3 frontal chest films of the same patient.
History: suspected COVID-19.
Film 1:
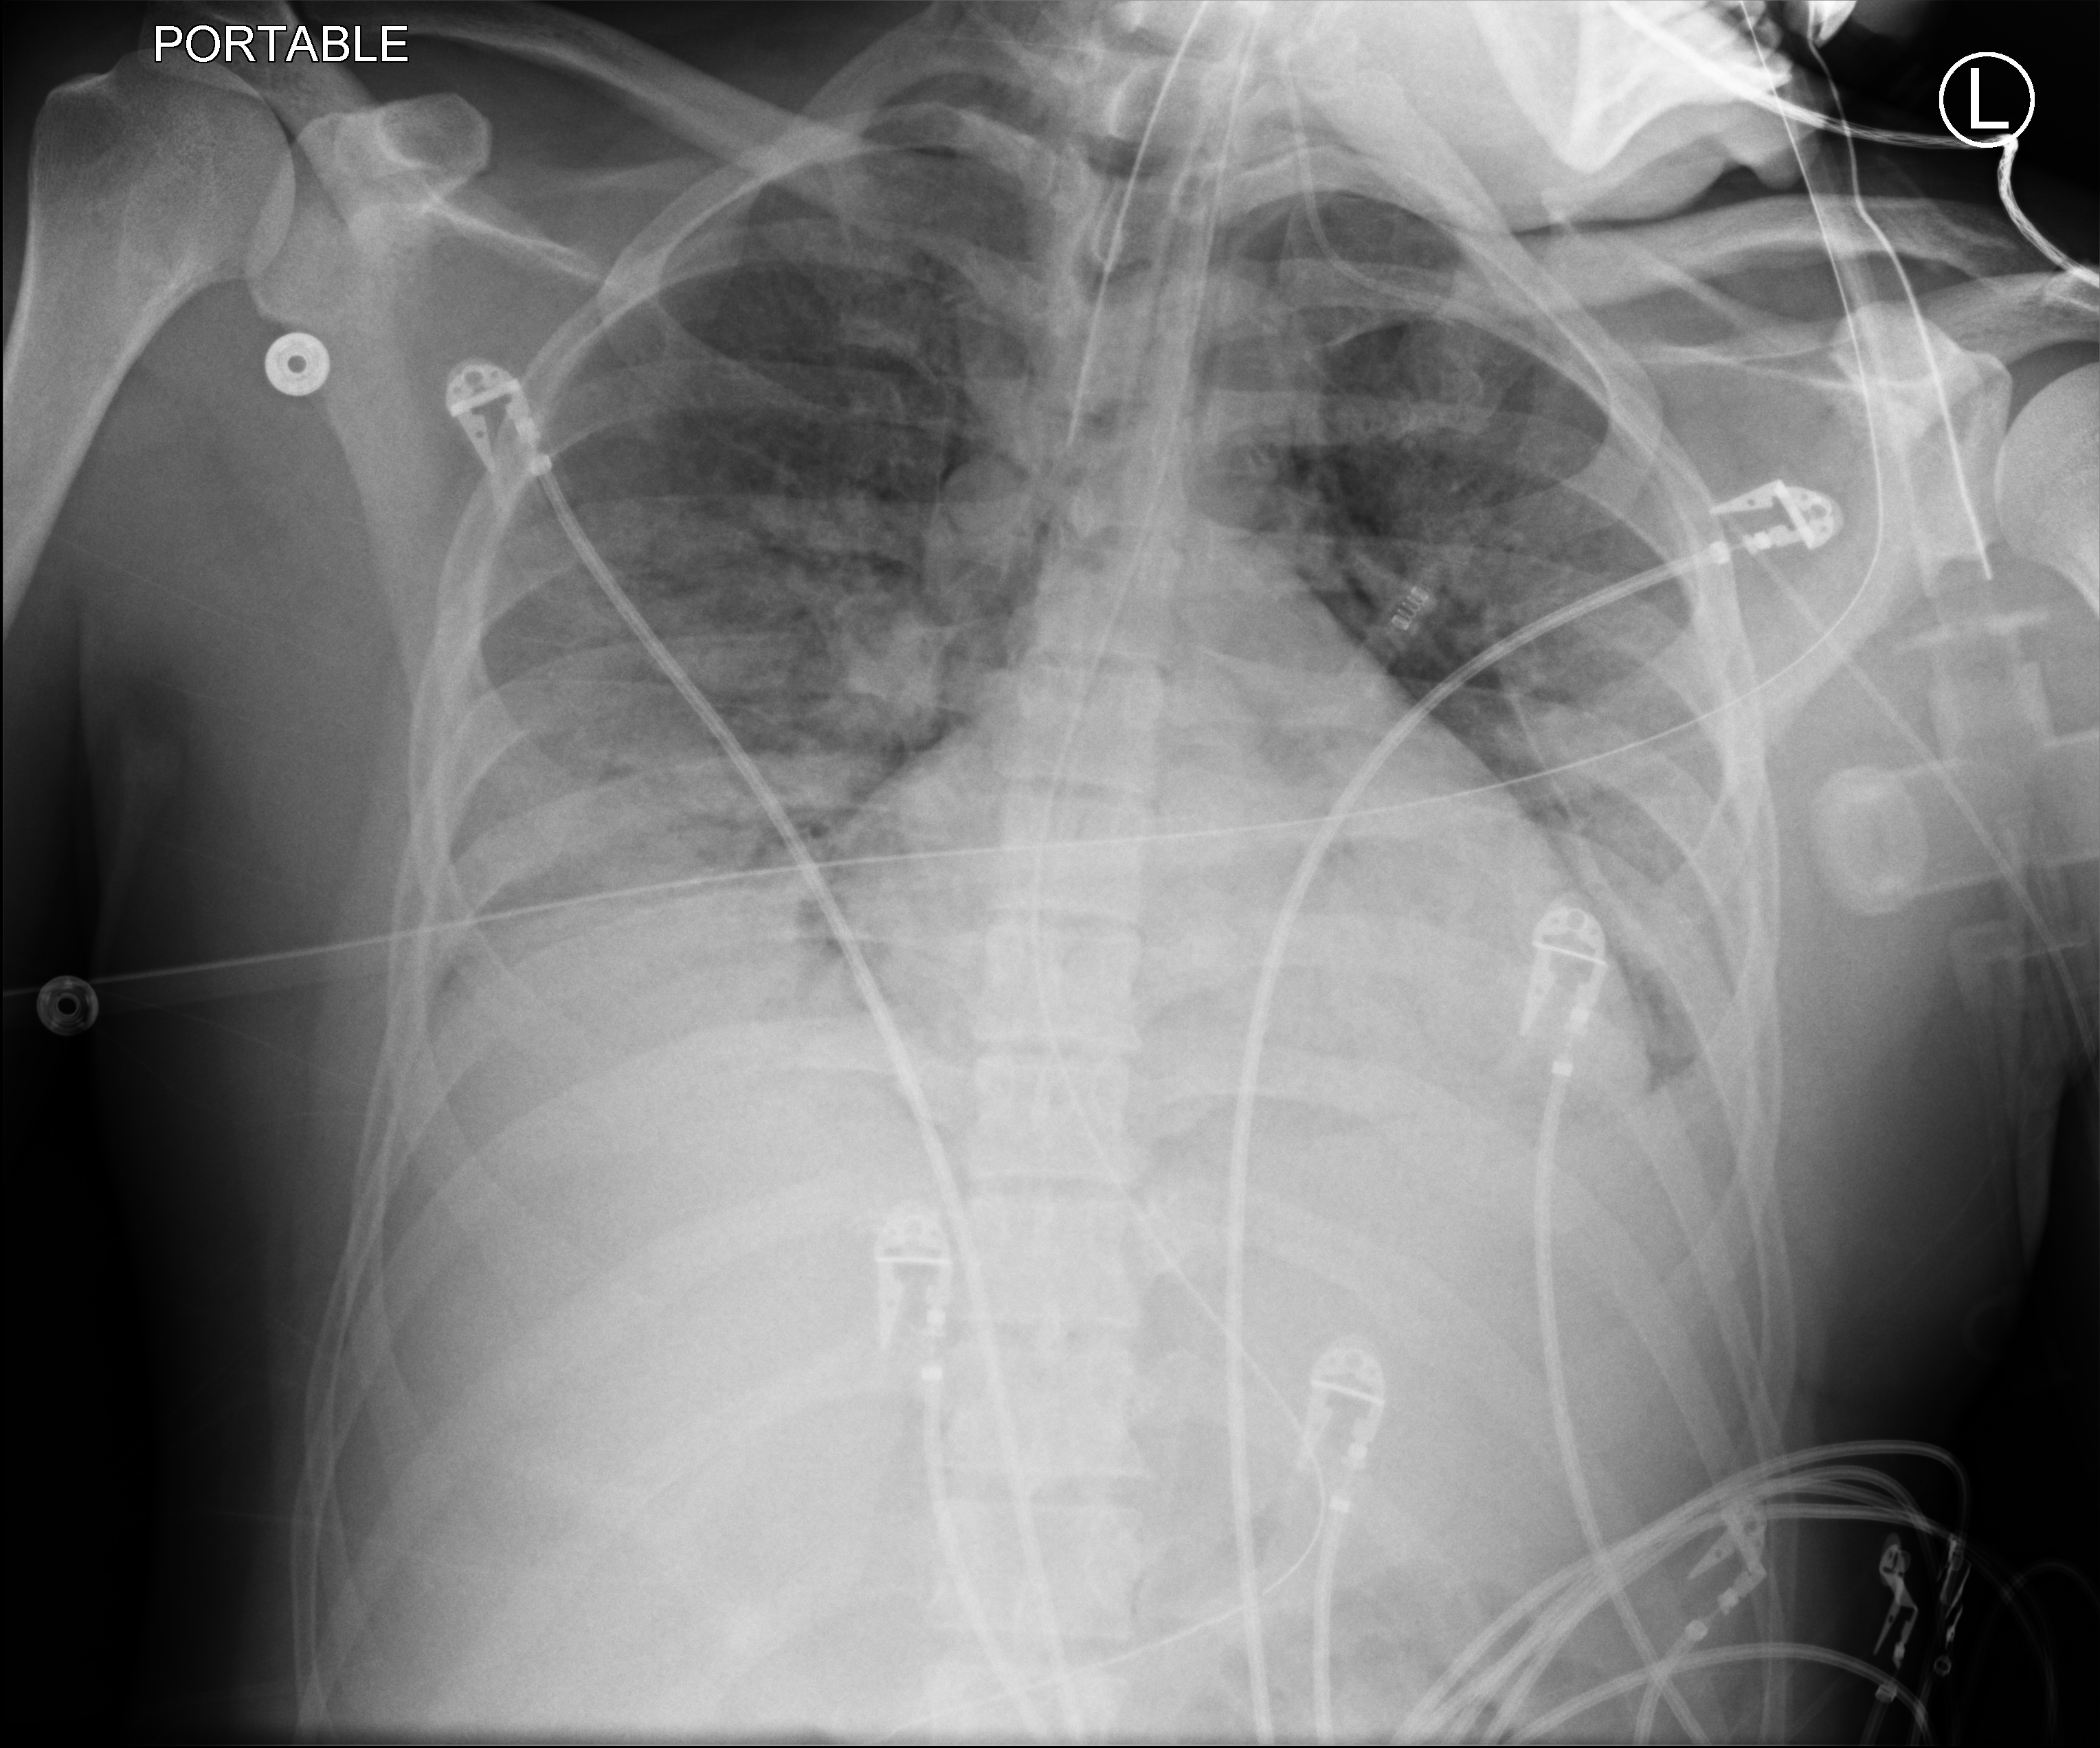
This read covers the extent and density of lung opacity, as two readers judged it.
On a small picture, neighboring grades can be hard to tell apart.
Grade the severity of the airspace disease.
Right lung: one reader saw mixed opacity, mostly consolidation, involving over 75%; the other saw mixed opacity, mostly ground-glass, involving over 75%. Left lung: one reader saw mixed opacity, mostly consolidation, involving 51–75%; the other saw mixed opacity, mostly ground-glass, involving over 75%.
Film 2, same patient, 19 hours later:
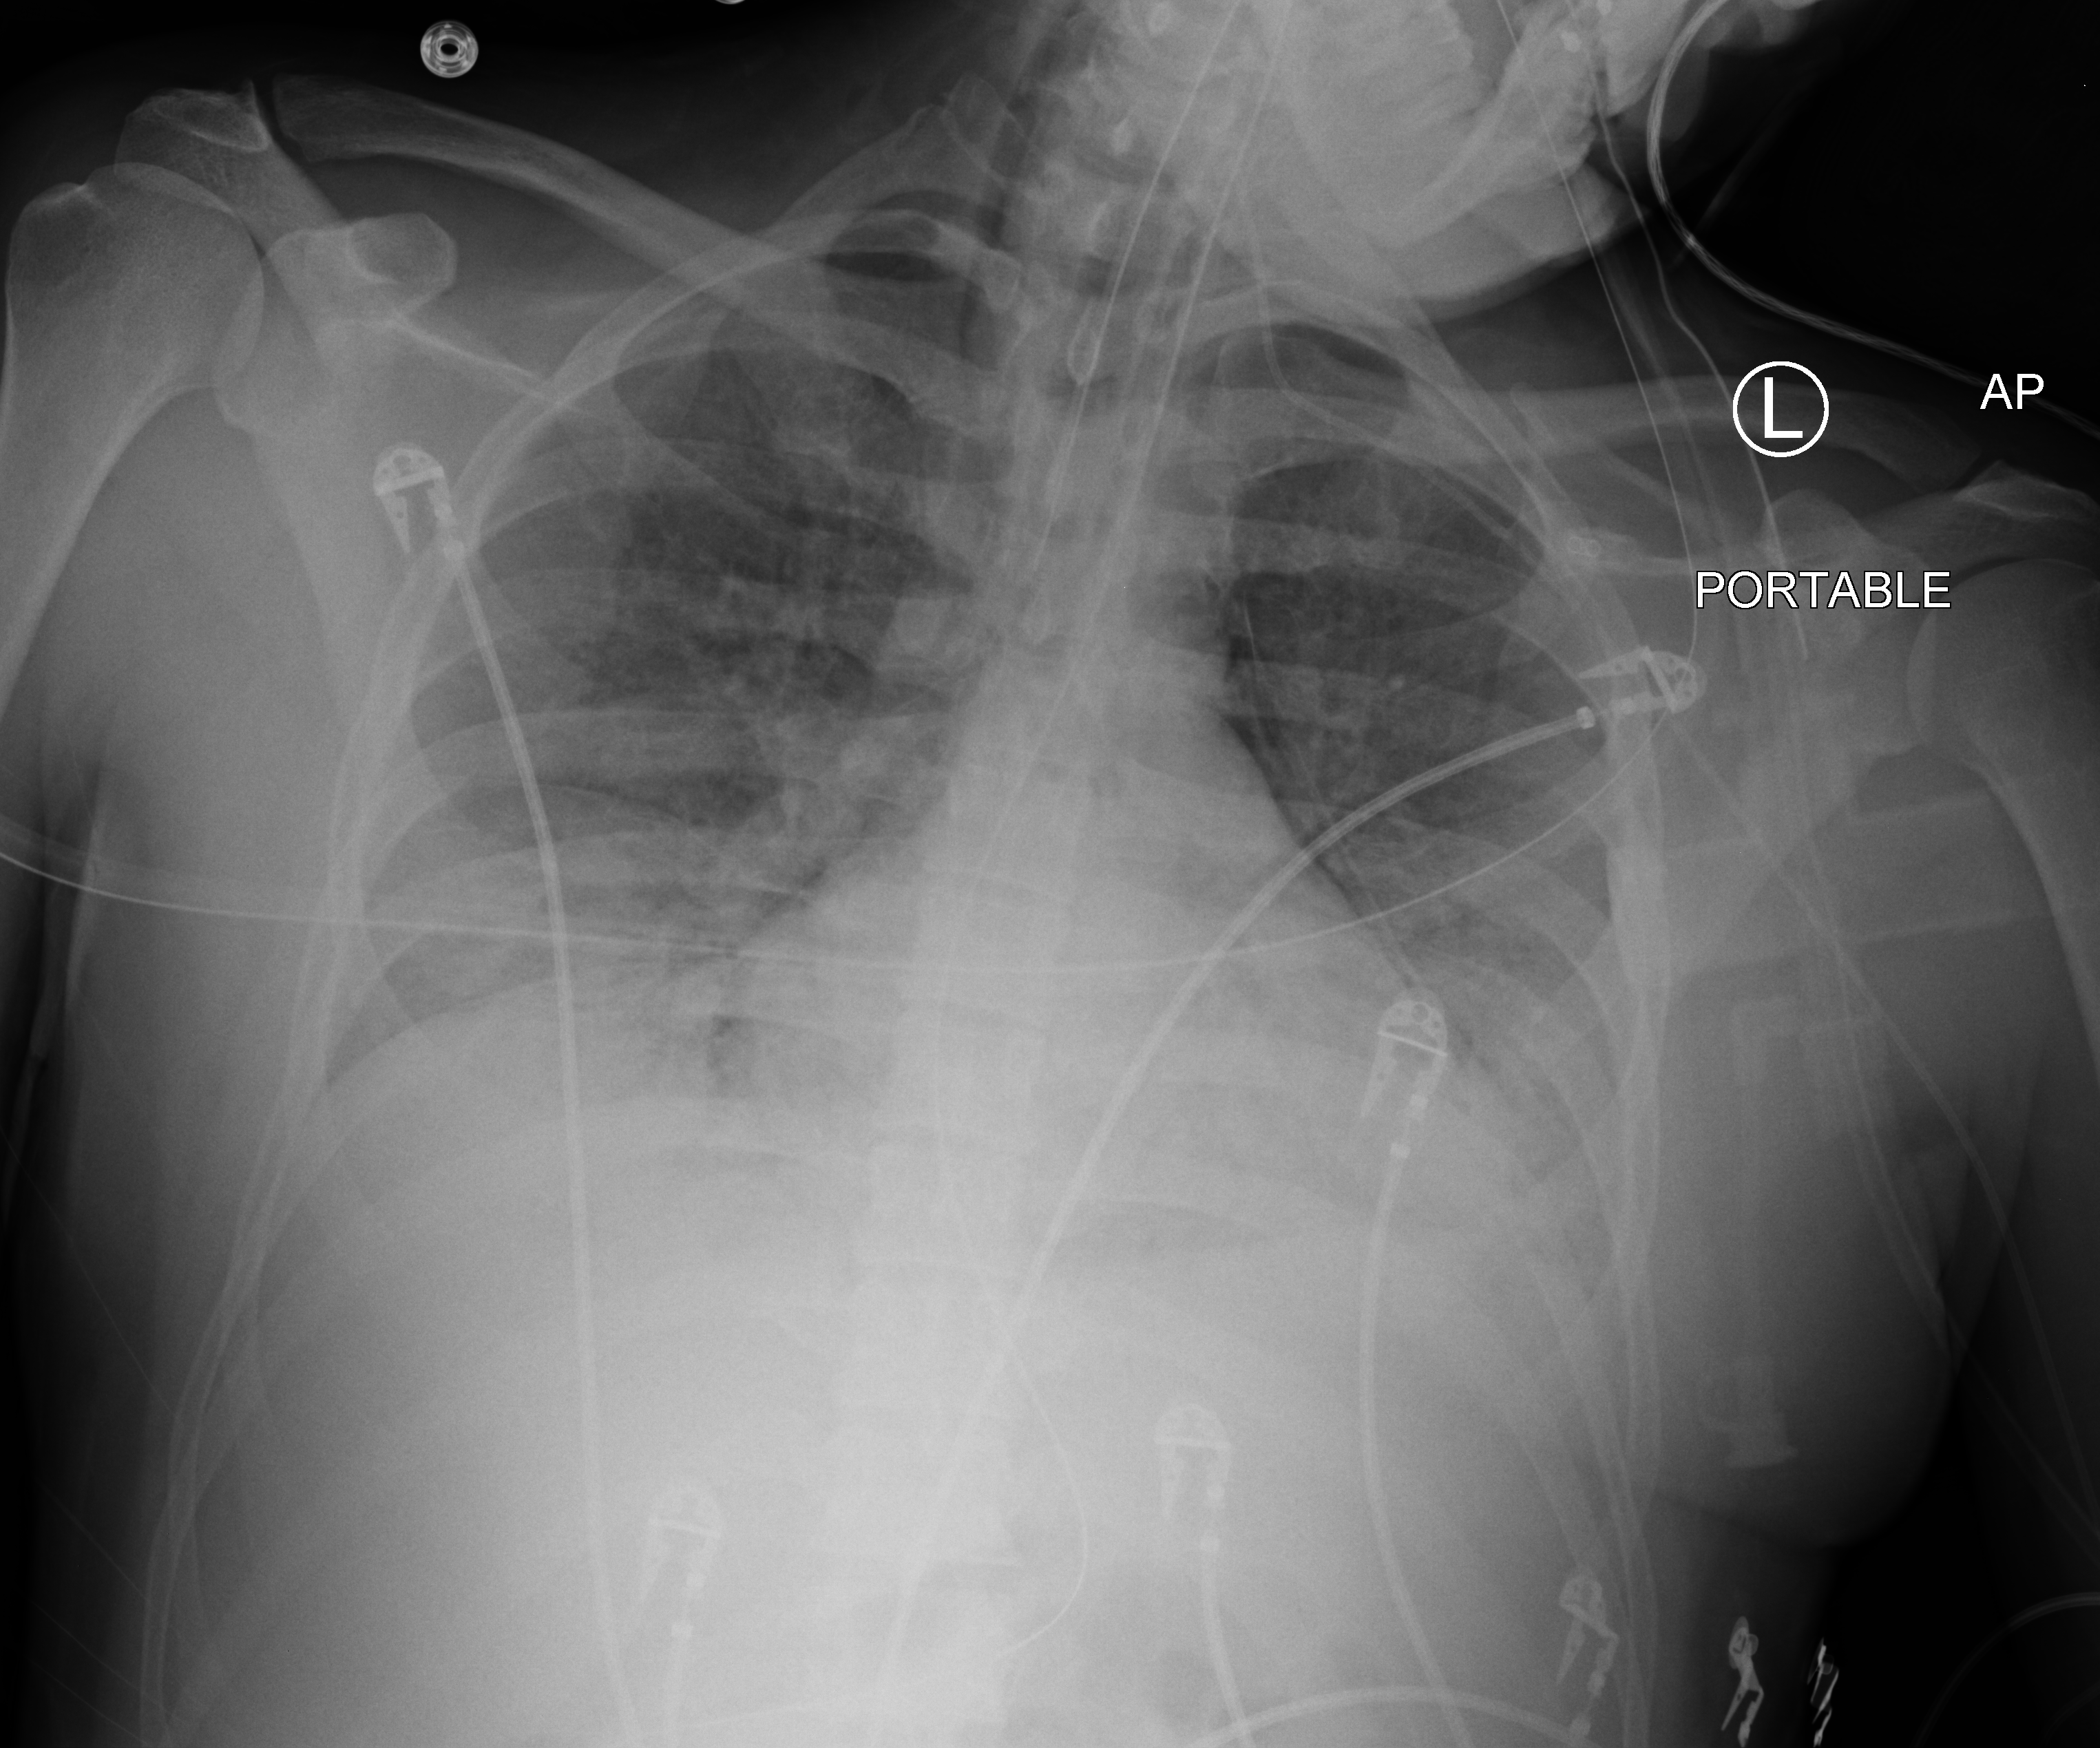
Right lung: one reader saw mixed opacity, mostly consolidation, involving over 75%; the other saw mixed opacity, mostly ground-glass, involving over 75%. Left lung: one reader saw mixed opacity, mostly consolidation, involving 51–75%; the other saw mixed opacity, mostly ground-glass, involving over 75%.
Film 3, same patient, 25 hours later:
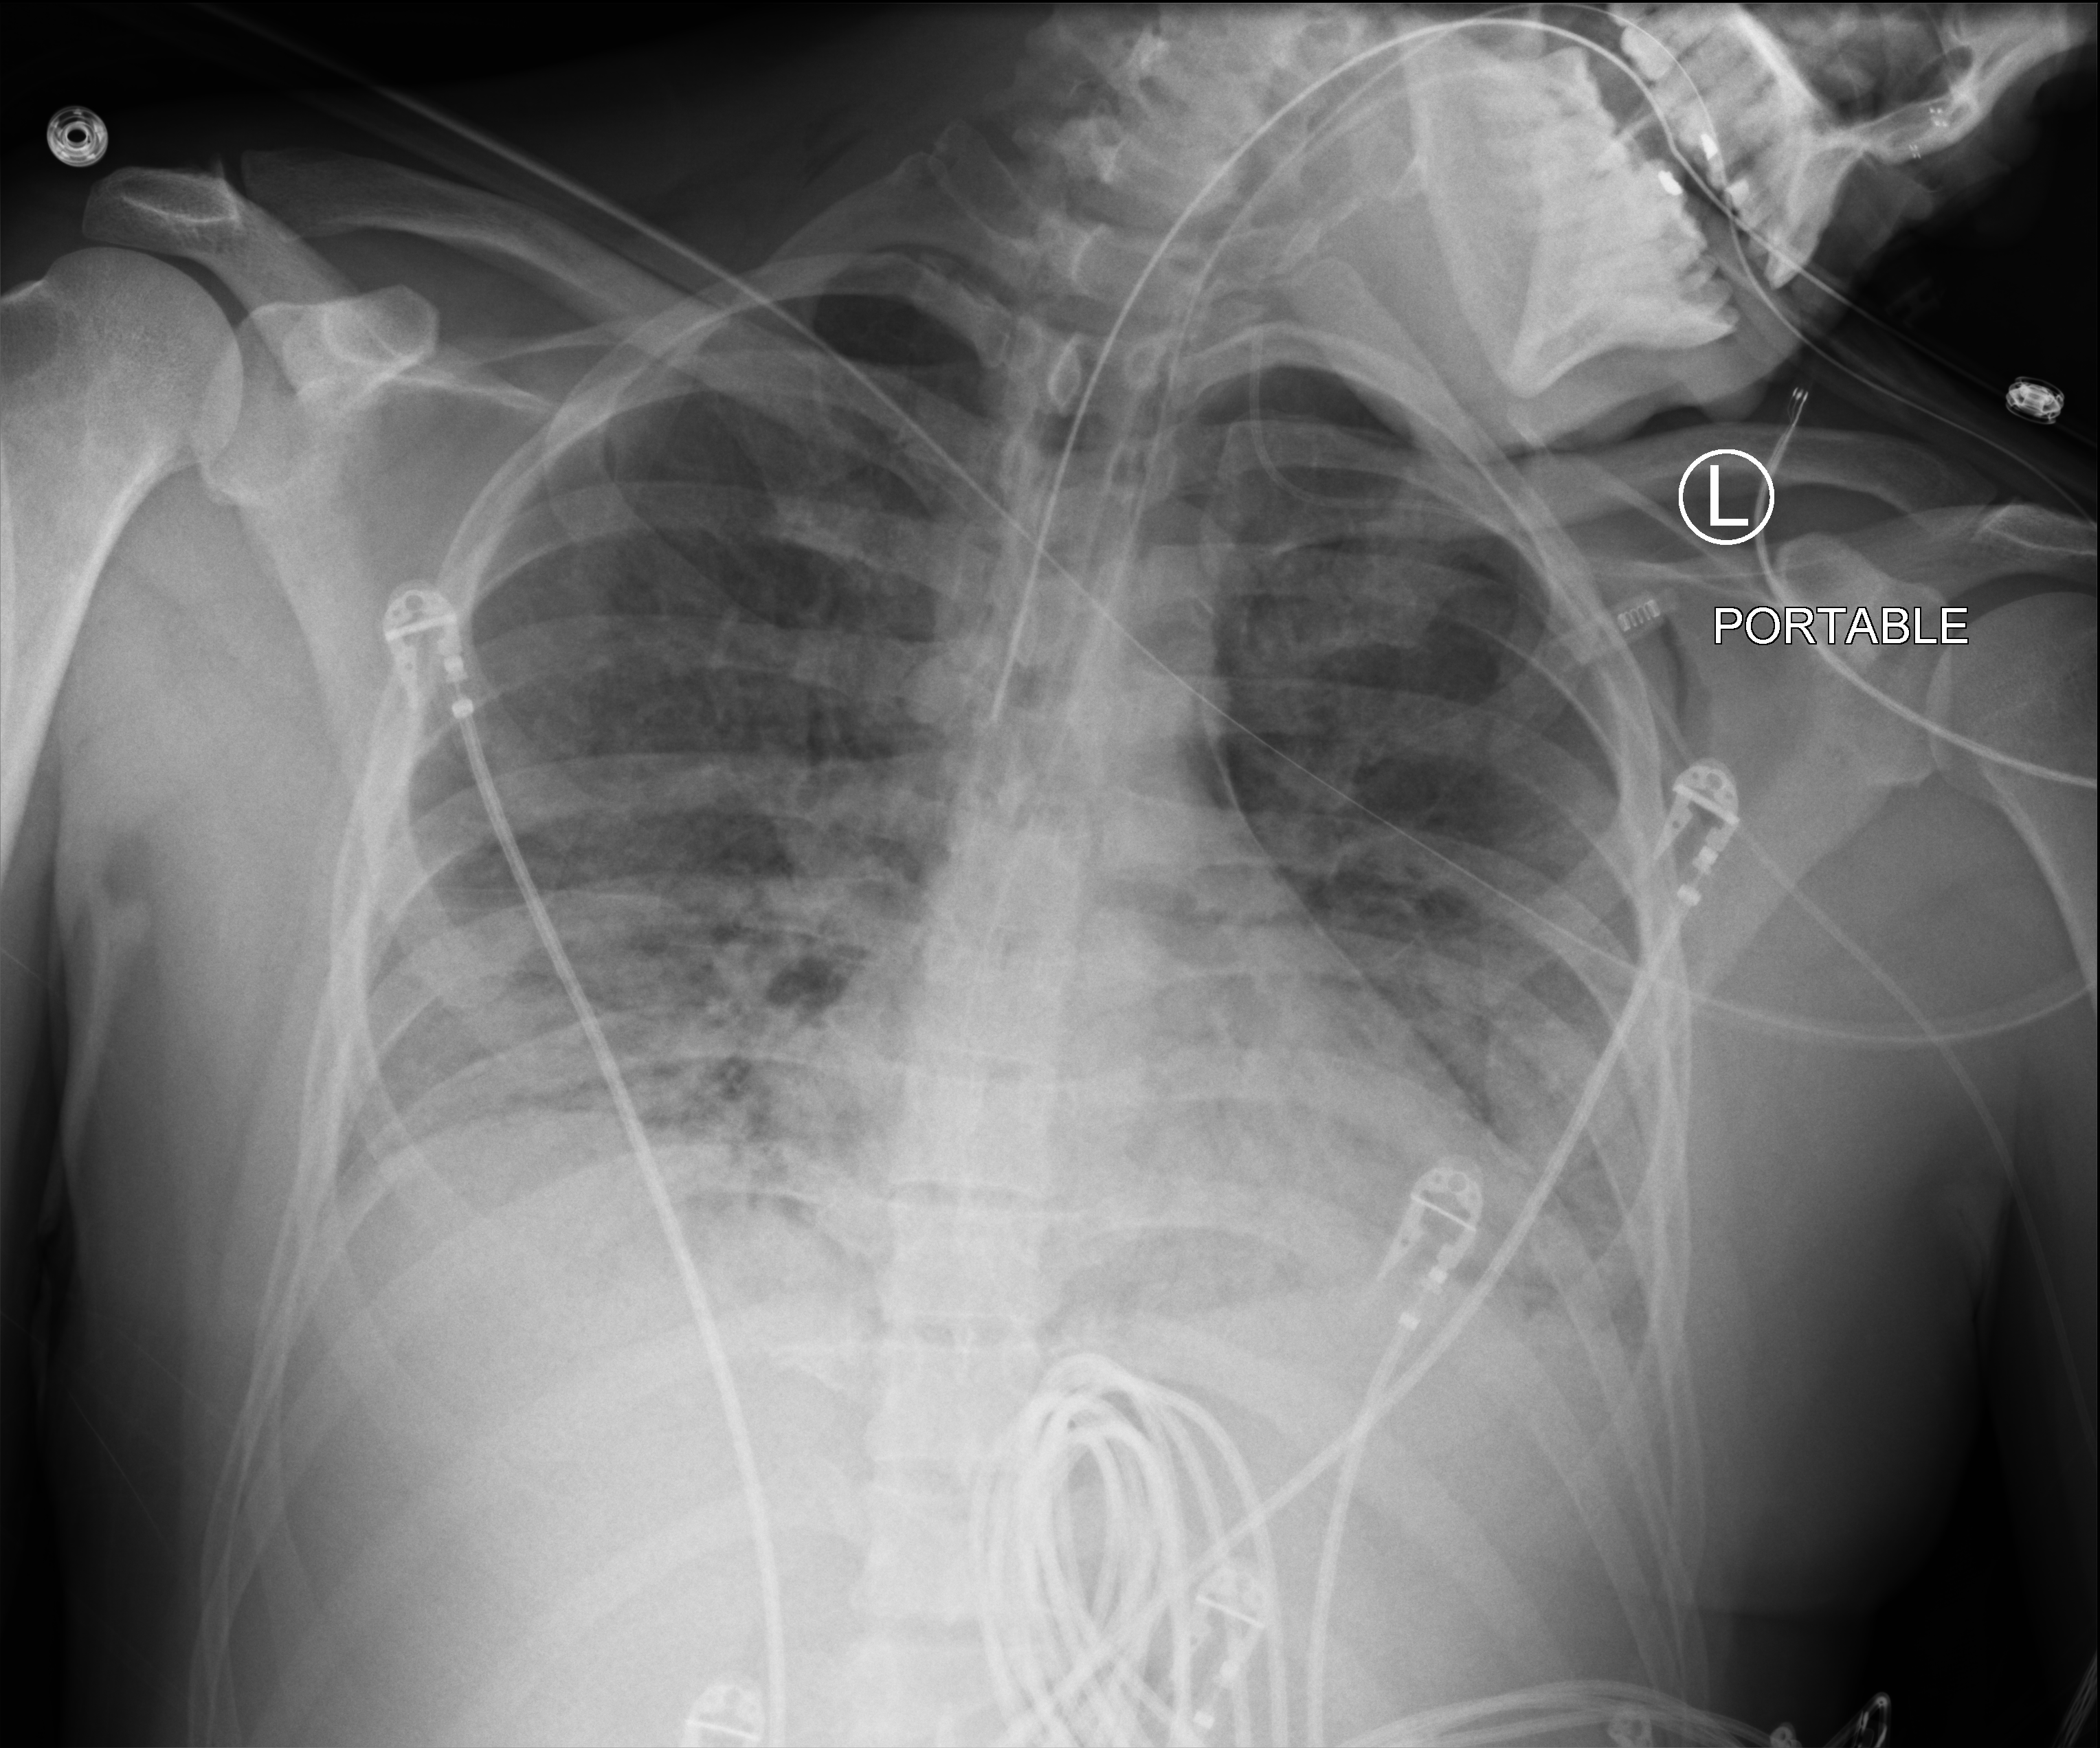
Right lung: one reader saw mixed opacity, mostly consolidation, involving 51–75%; the other saw mixed opacity, mostly ground-glass, involving over 75%. Left lung: one reader saw mixed opacity, mostly consolidation, involving 51–75%; the other saw mixed opacity, mostly ground-glass, involving 51–75%.
Mean total extent fell from 7.5 of 8 on the first film to 6.5 on the last.